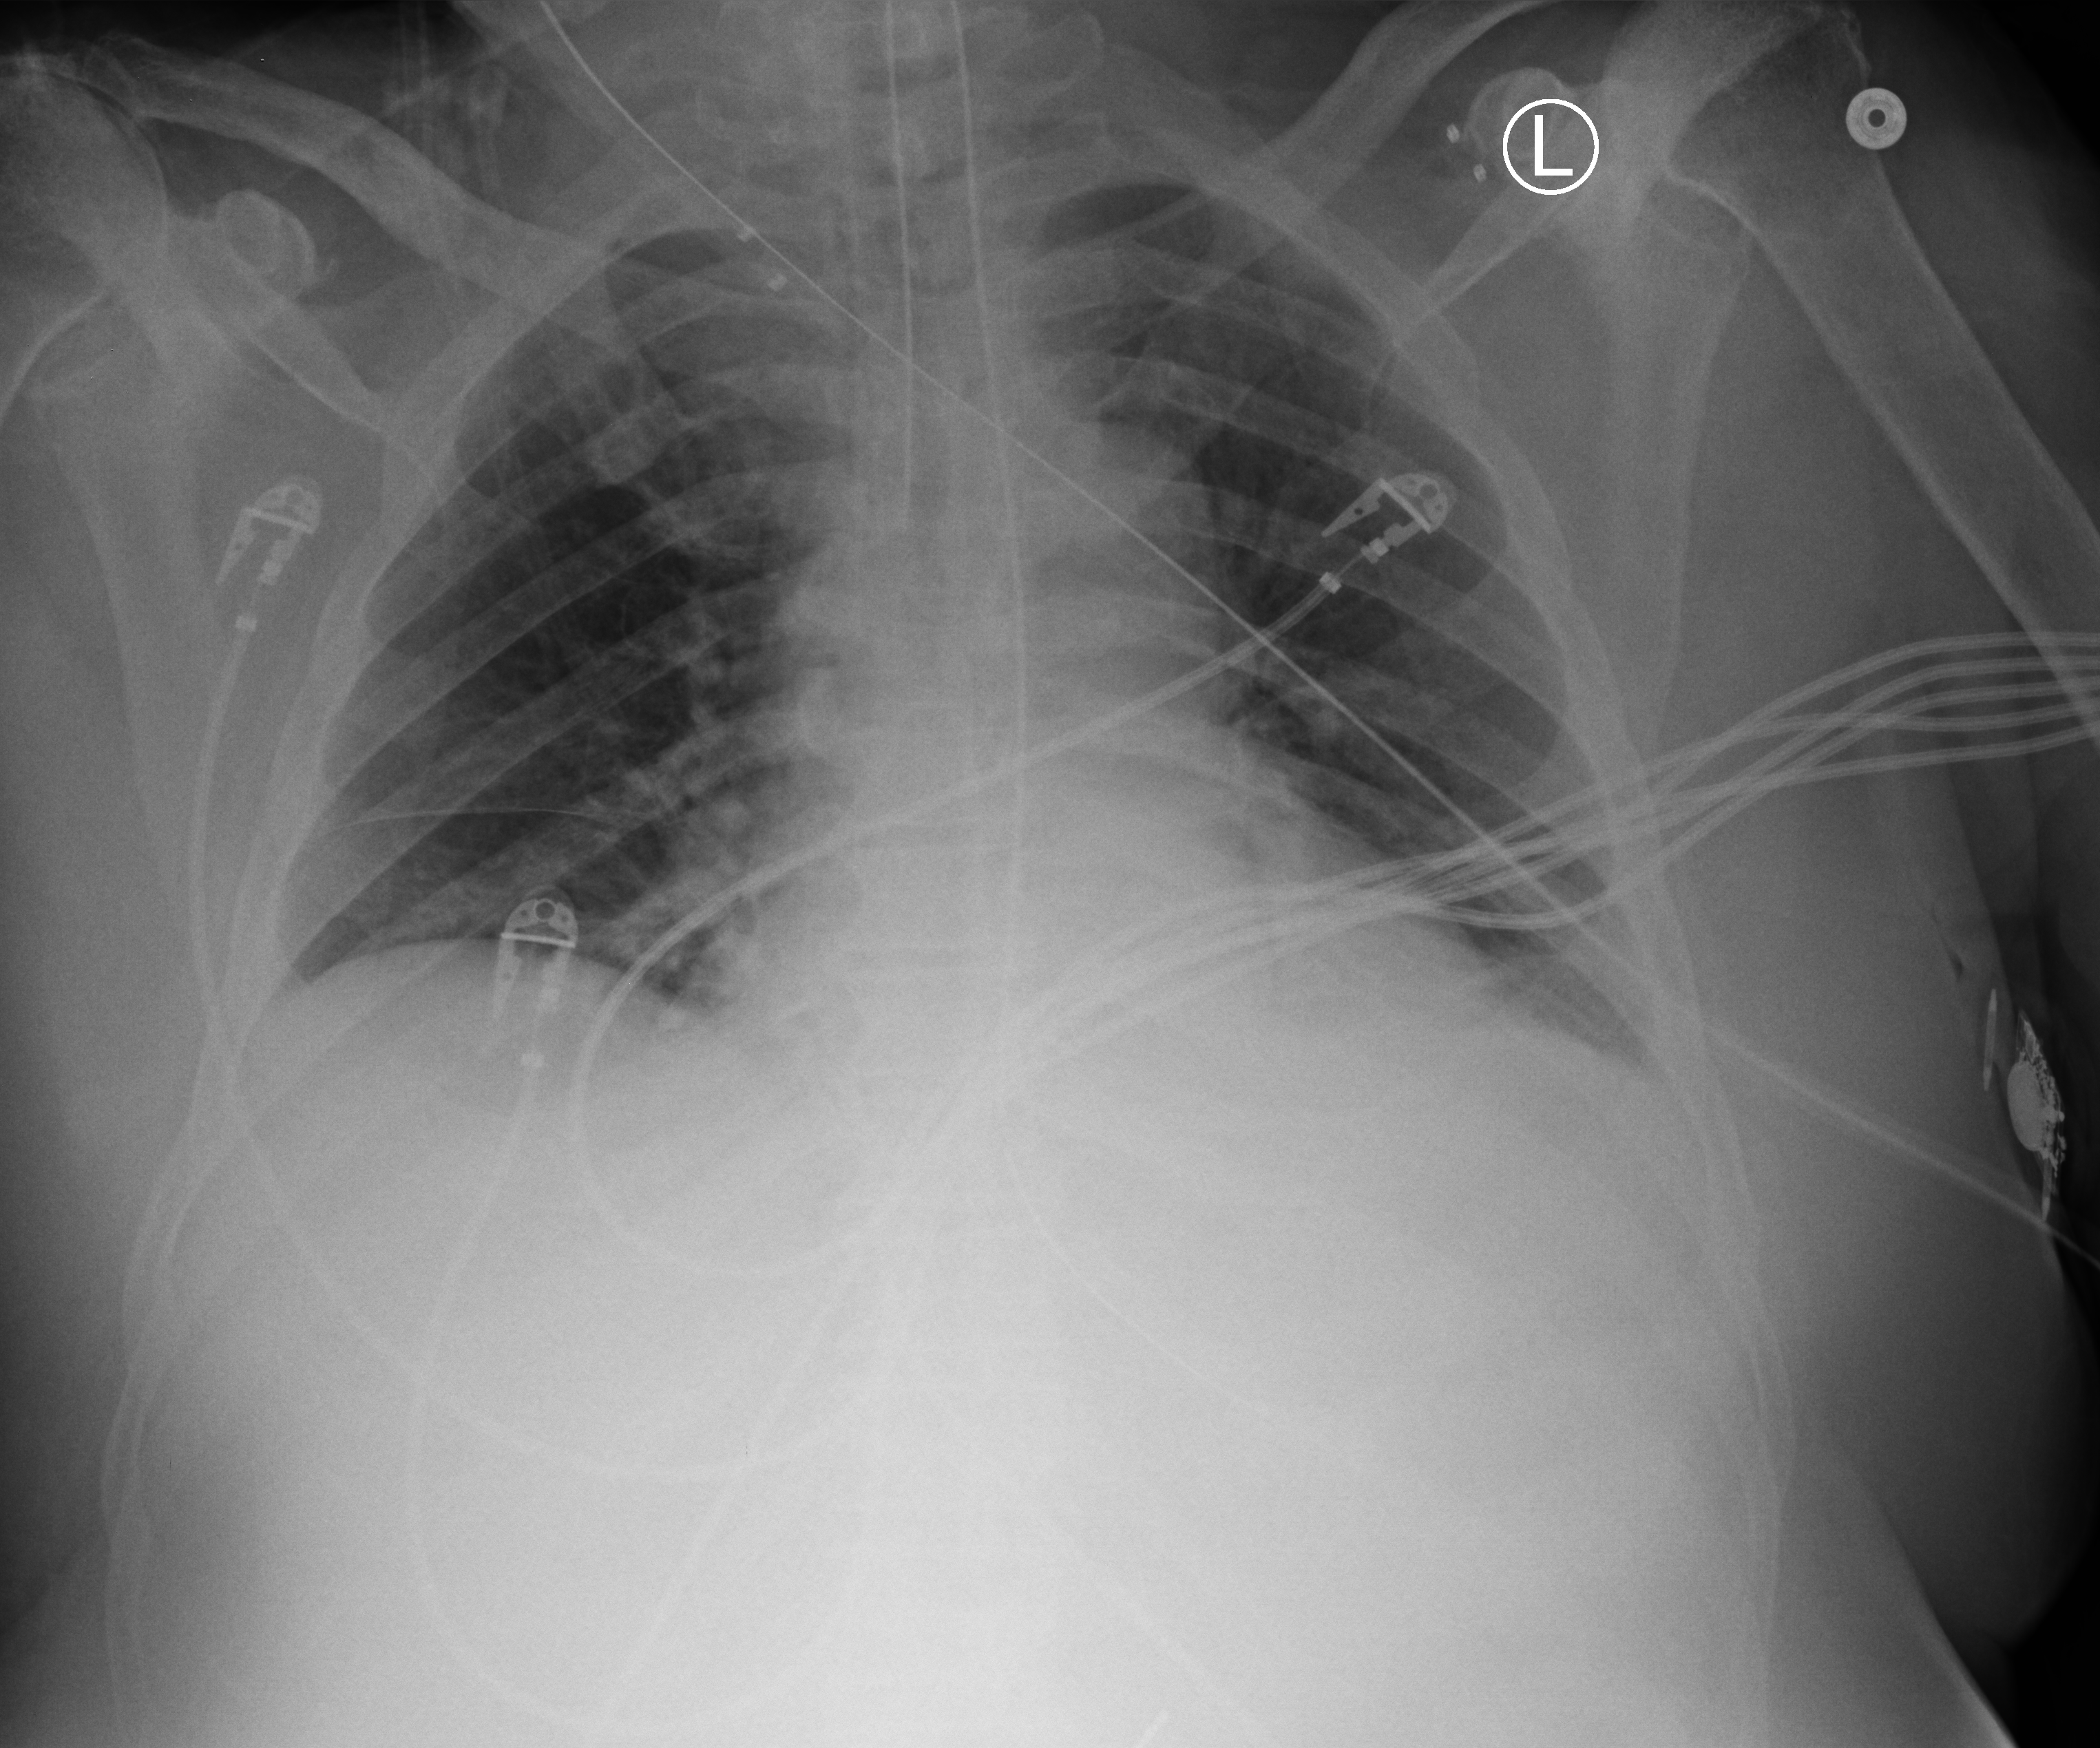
Chest X-ray, frontal view.
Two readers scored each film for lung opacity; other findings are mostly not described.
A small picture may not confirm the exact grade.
Right lung: clear. Left lung: ground-glass opacity, involving under 25%.